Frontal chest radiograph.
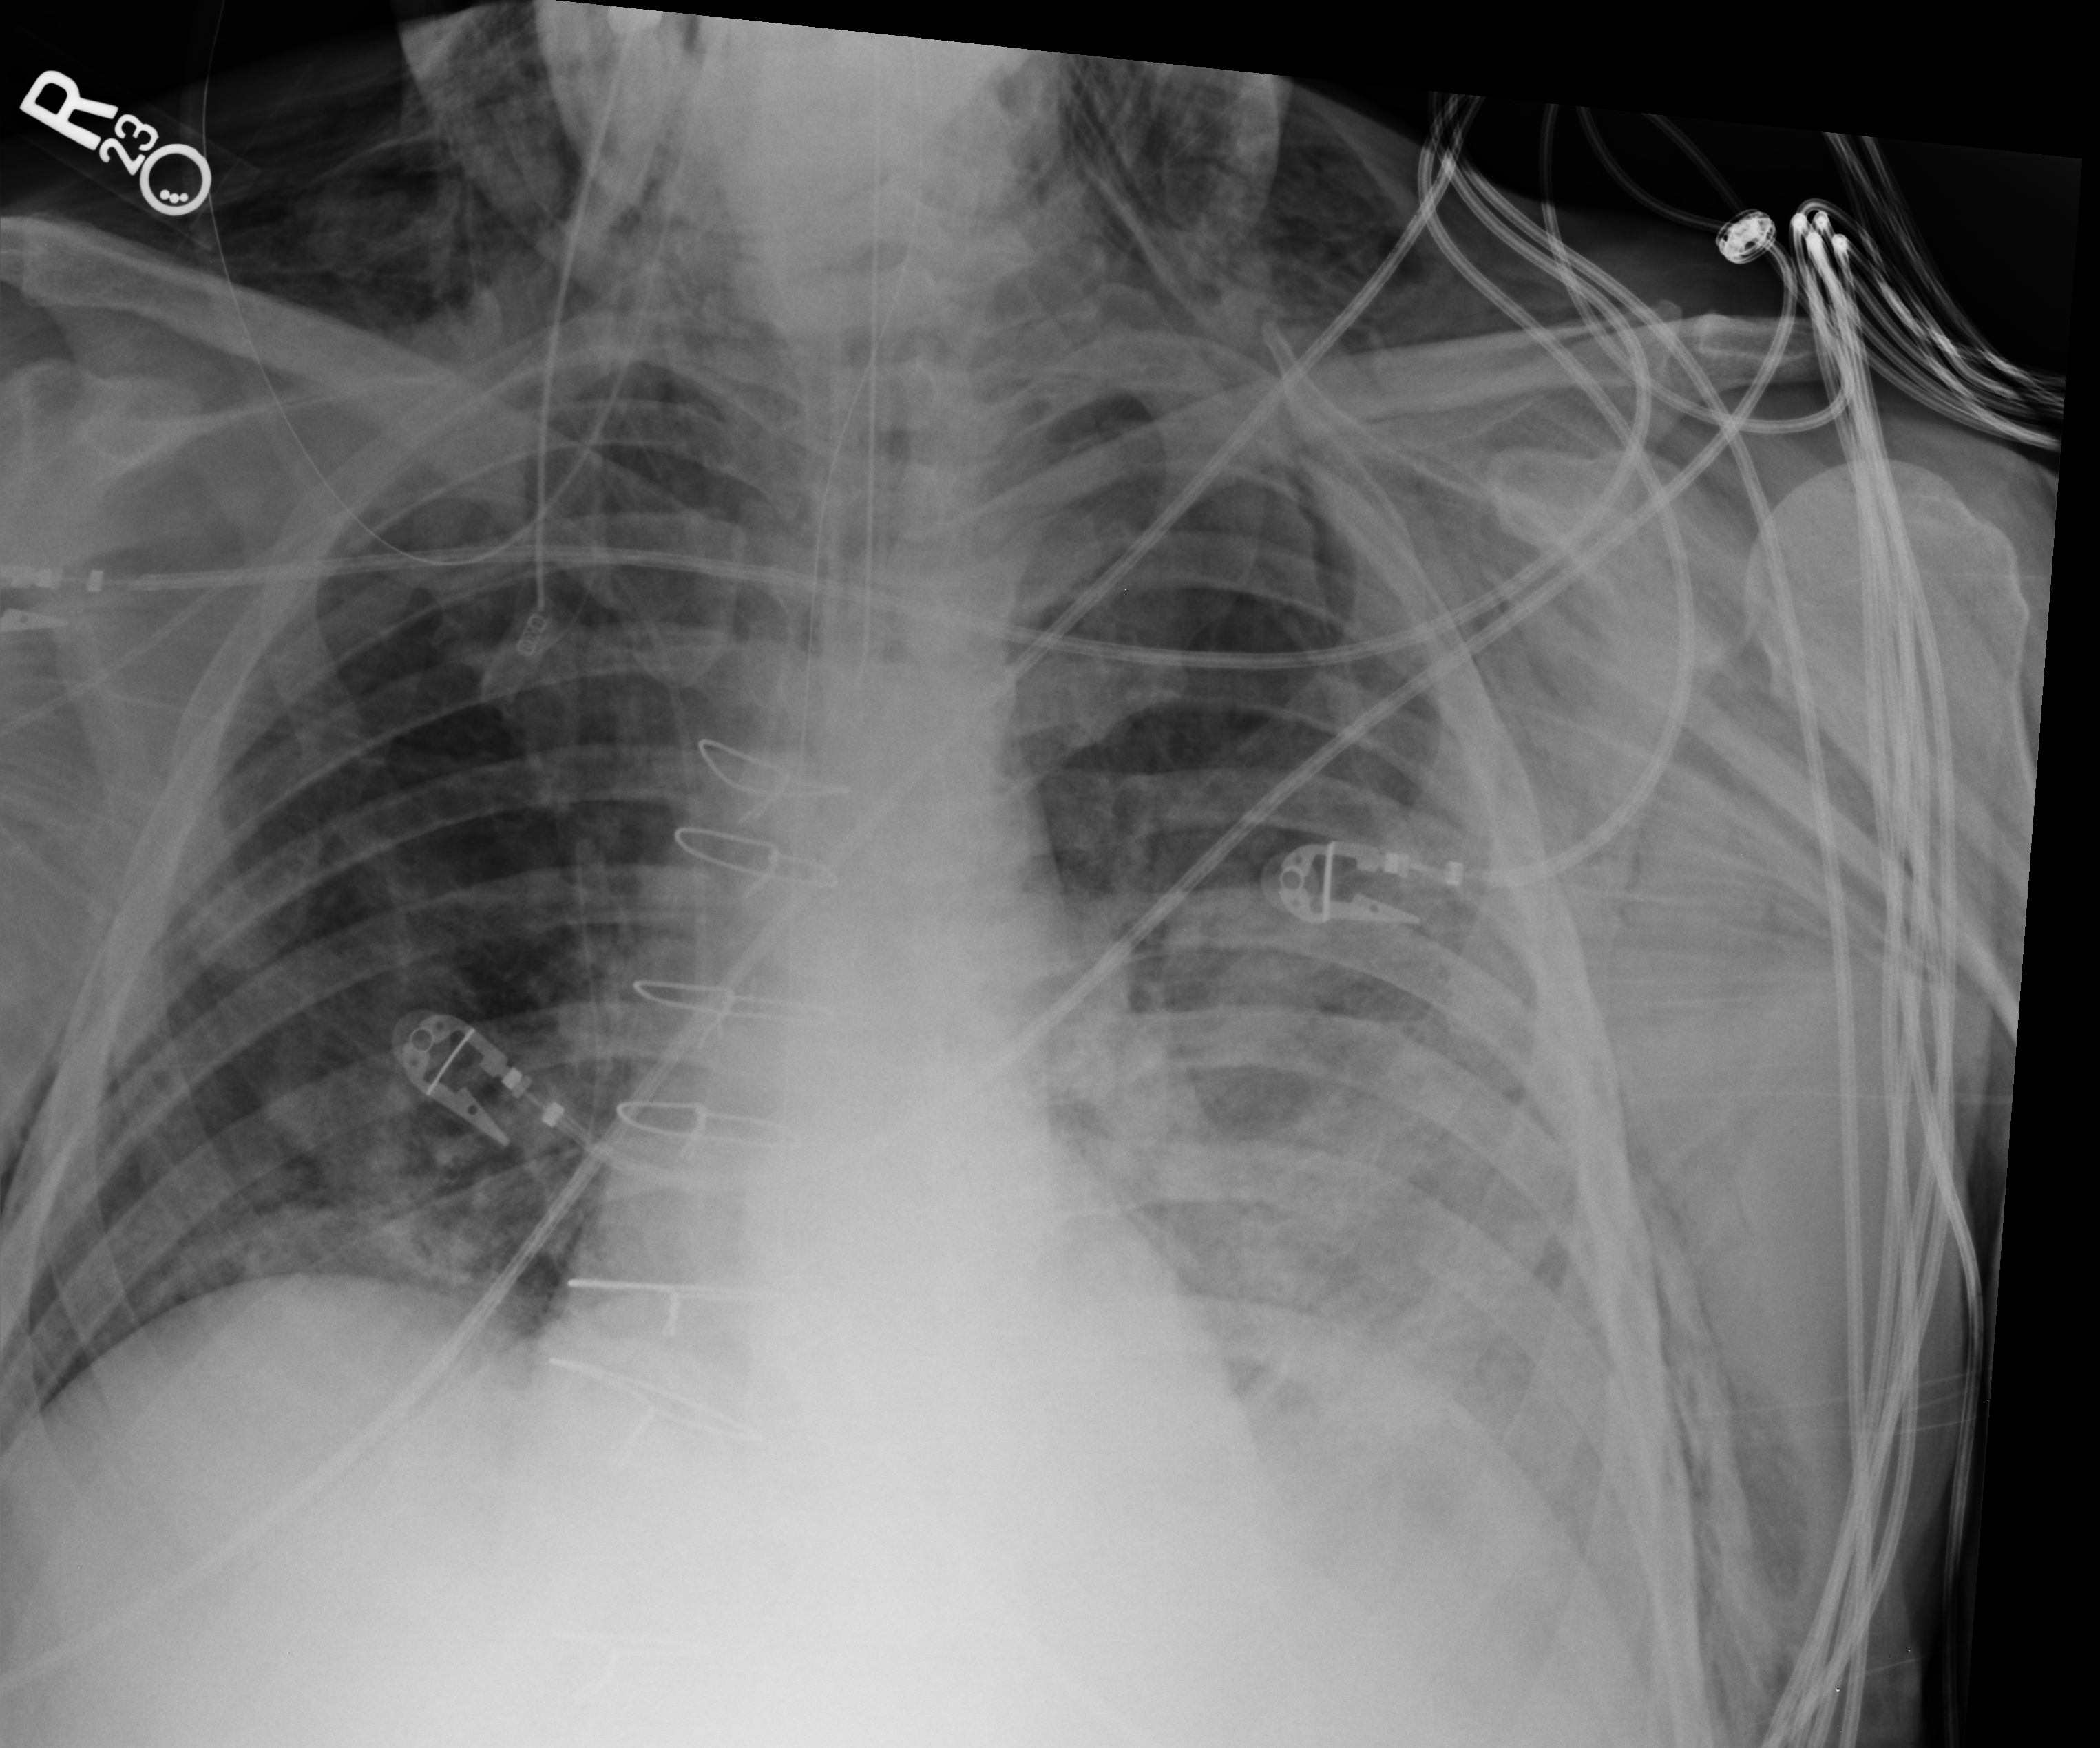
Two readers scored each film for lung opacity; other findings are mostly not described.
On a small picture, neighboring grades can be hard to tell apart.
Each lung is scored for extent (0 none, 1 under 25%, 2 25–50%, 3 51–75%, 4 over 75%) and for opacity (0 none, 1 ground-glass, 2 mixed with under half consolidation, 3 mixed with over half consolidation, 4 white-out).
Reader 1: extent right 2, left 3 (total 5); opacity right 1, left 3 (total 4).
Reader 2: extent right 2, left 3 (total 5); opacity right 2, left 3 (total 5).